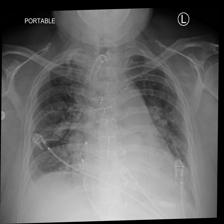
Frontal chest film.
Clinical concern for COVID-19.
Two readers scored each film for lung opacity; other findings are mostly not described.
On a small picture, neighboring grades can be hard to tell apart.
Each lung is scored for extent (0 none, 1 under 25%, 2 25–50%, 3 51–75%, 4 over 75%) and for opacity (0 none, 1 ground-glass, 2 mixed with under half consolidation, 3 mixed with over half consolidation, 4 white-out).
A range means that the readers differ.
Right lung extent 3, opacity 1–2; left lung extent 3, opacity 2. Mean totals: extent 6 of 8, opacity 3.5 of 8.